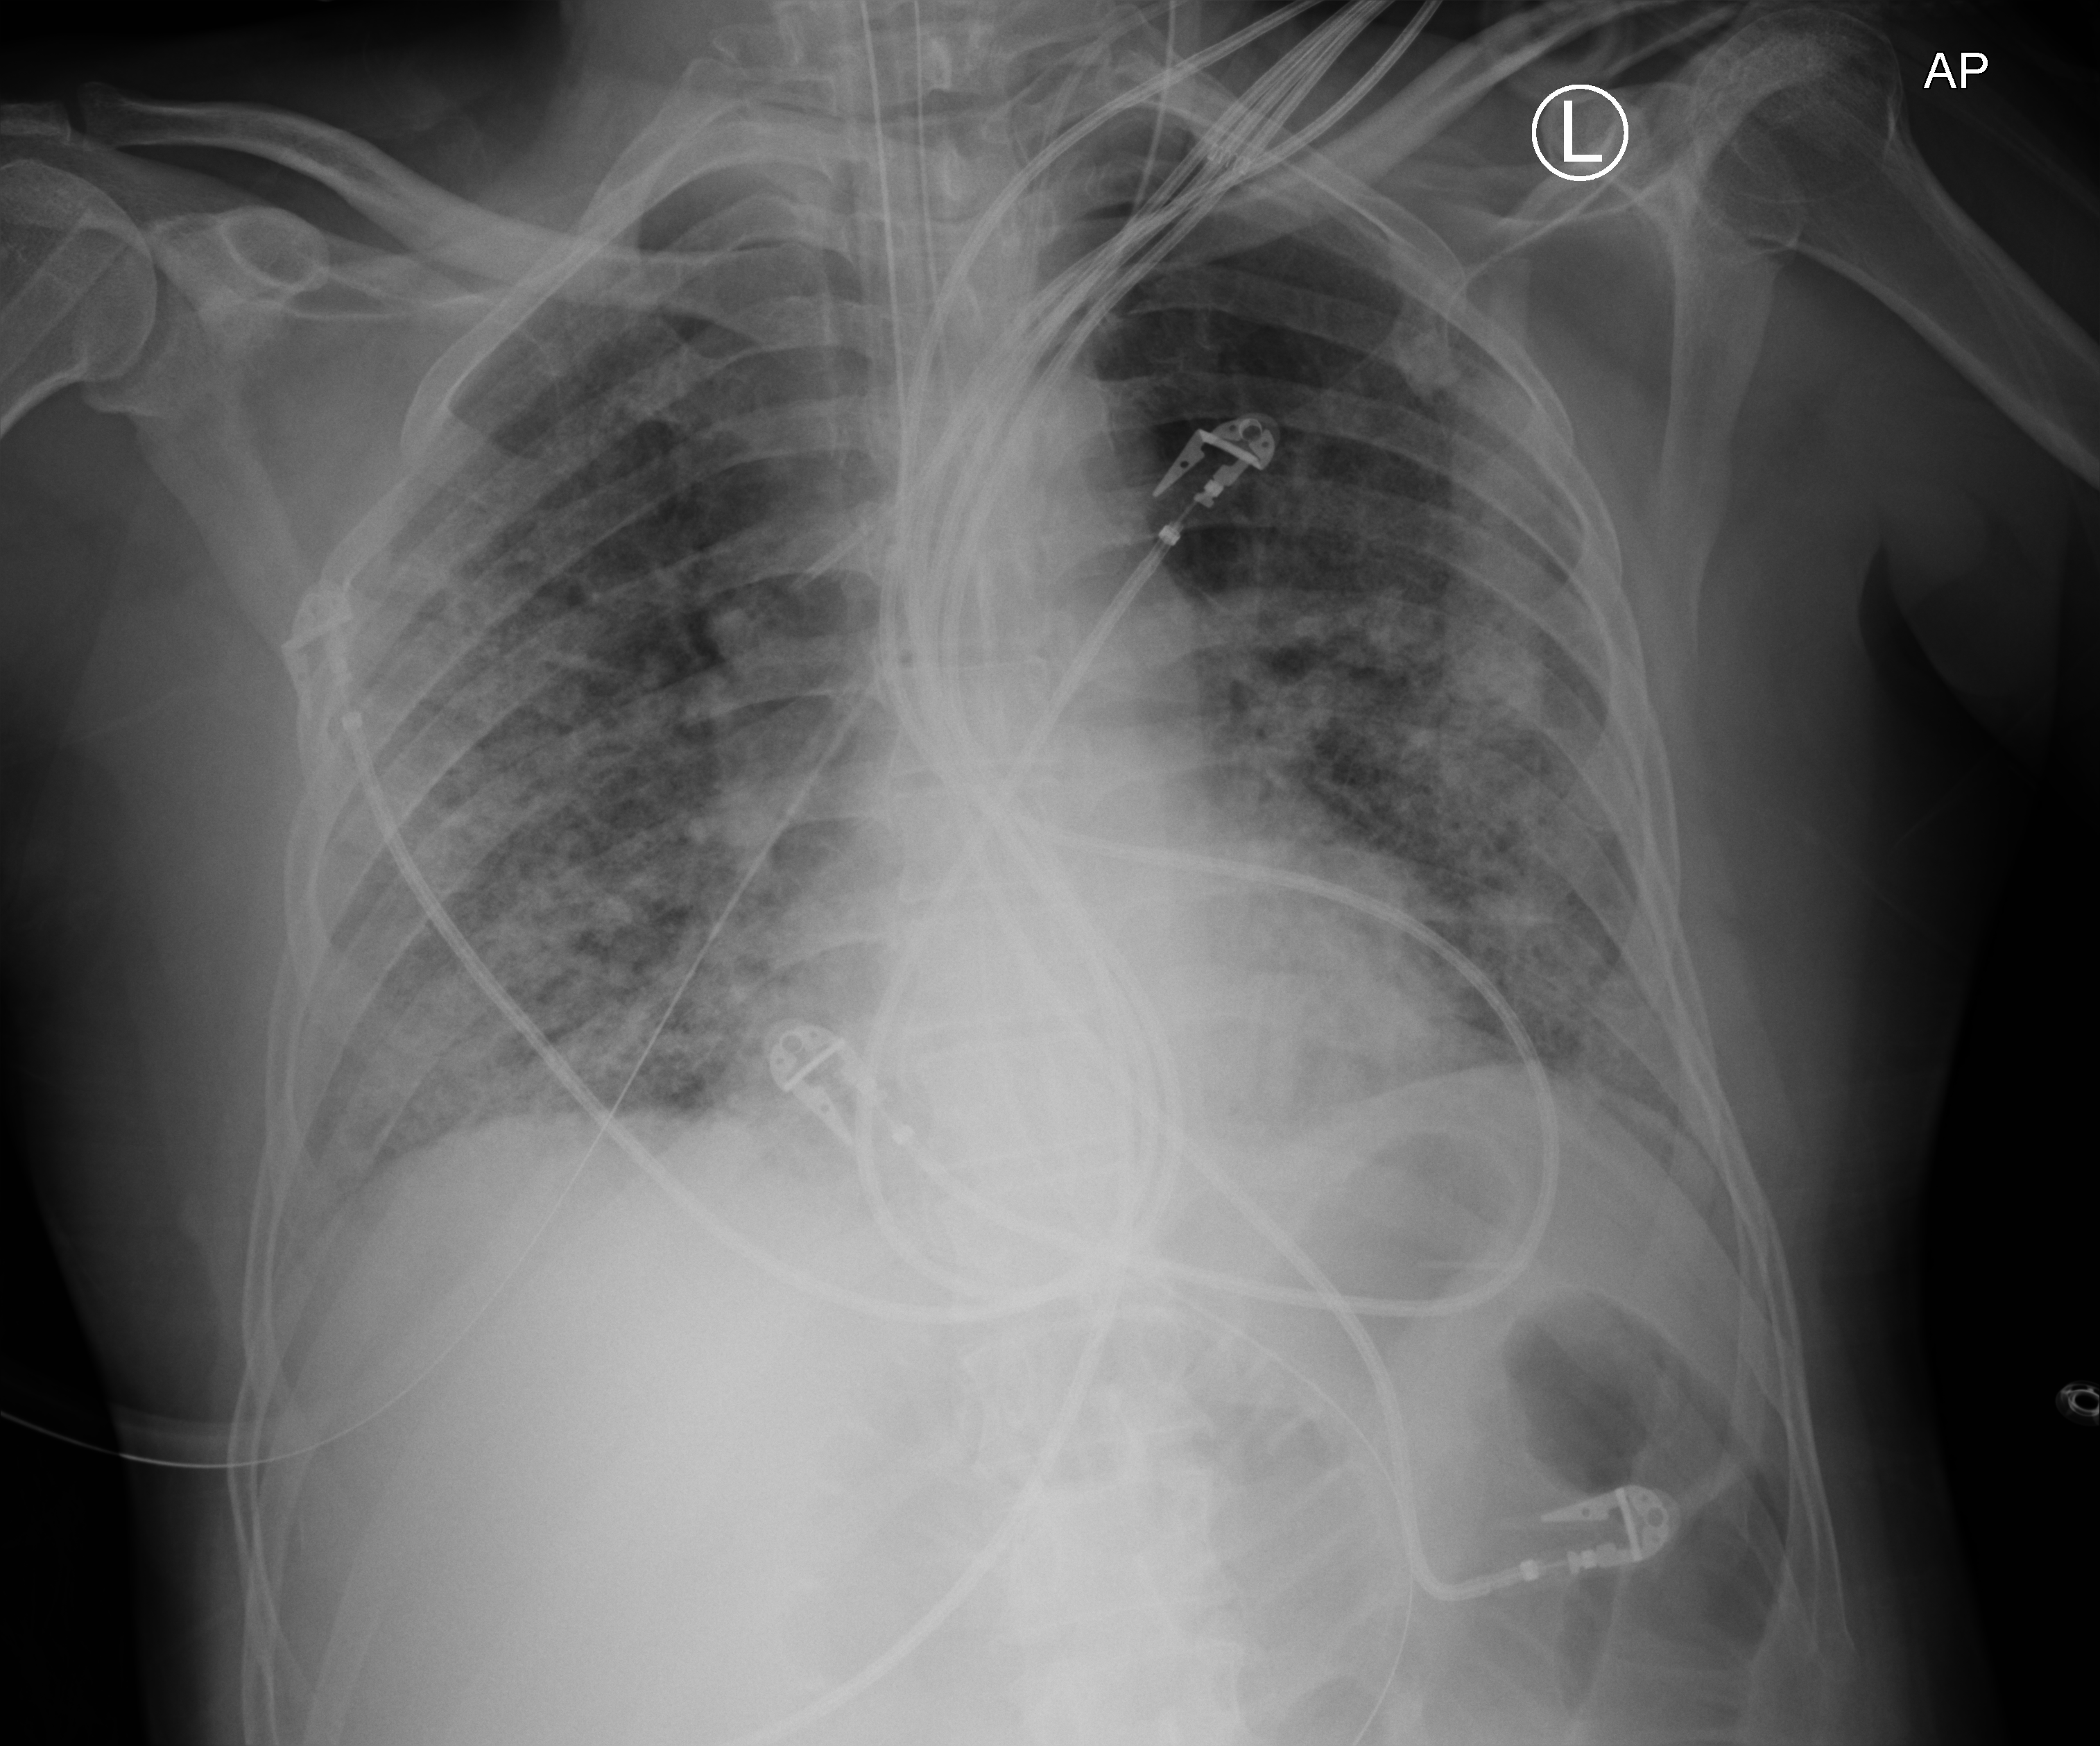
Frontal chest film.
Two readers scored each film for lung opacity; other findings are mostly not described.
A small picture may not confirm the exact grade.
Right lung: one reader saw mixed opacity, mostly consolidation, involving over 75%; the other saw mixed opacity, mostly ground-glass, involving over 75%. Left lung: one reader saw mixed opacity, mostly consolidation, involving 51–75%; the other saw mixed opacity, mostly ground-glass, involving 51–75%.